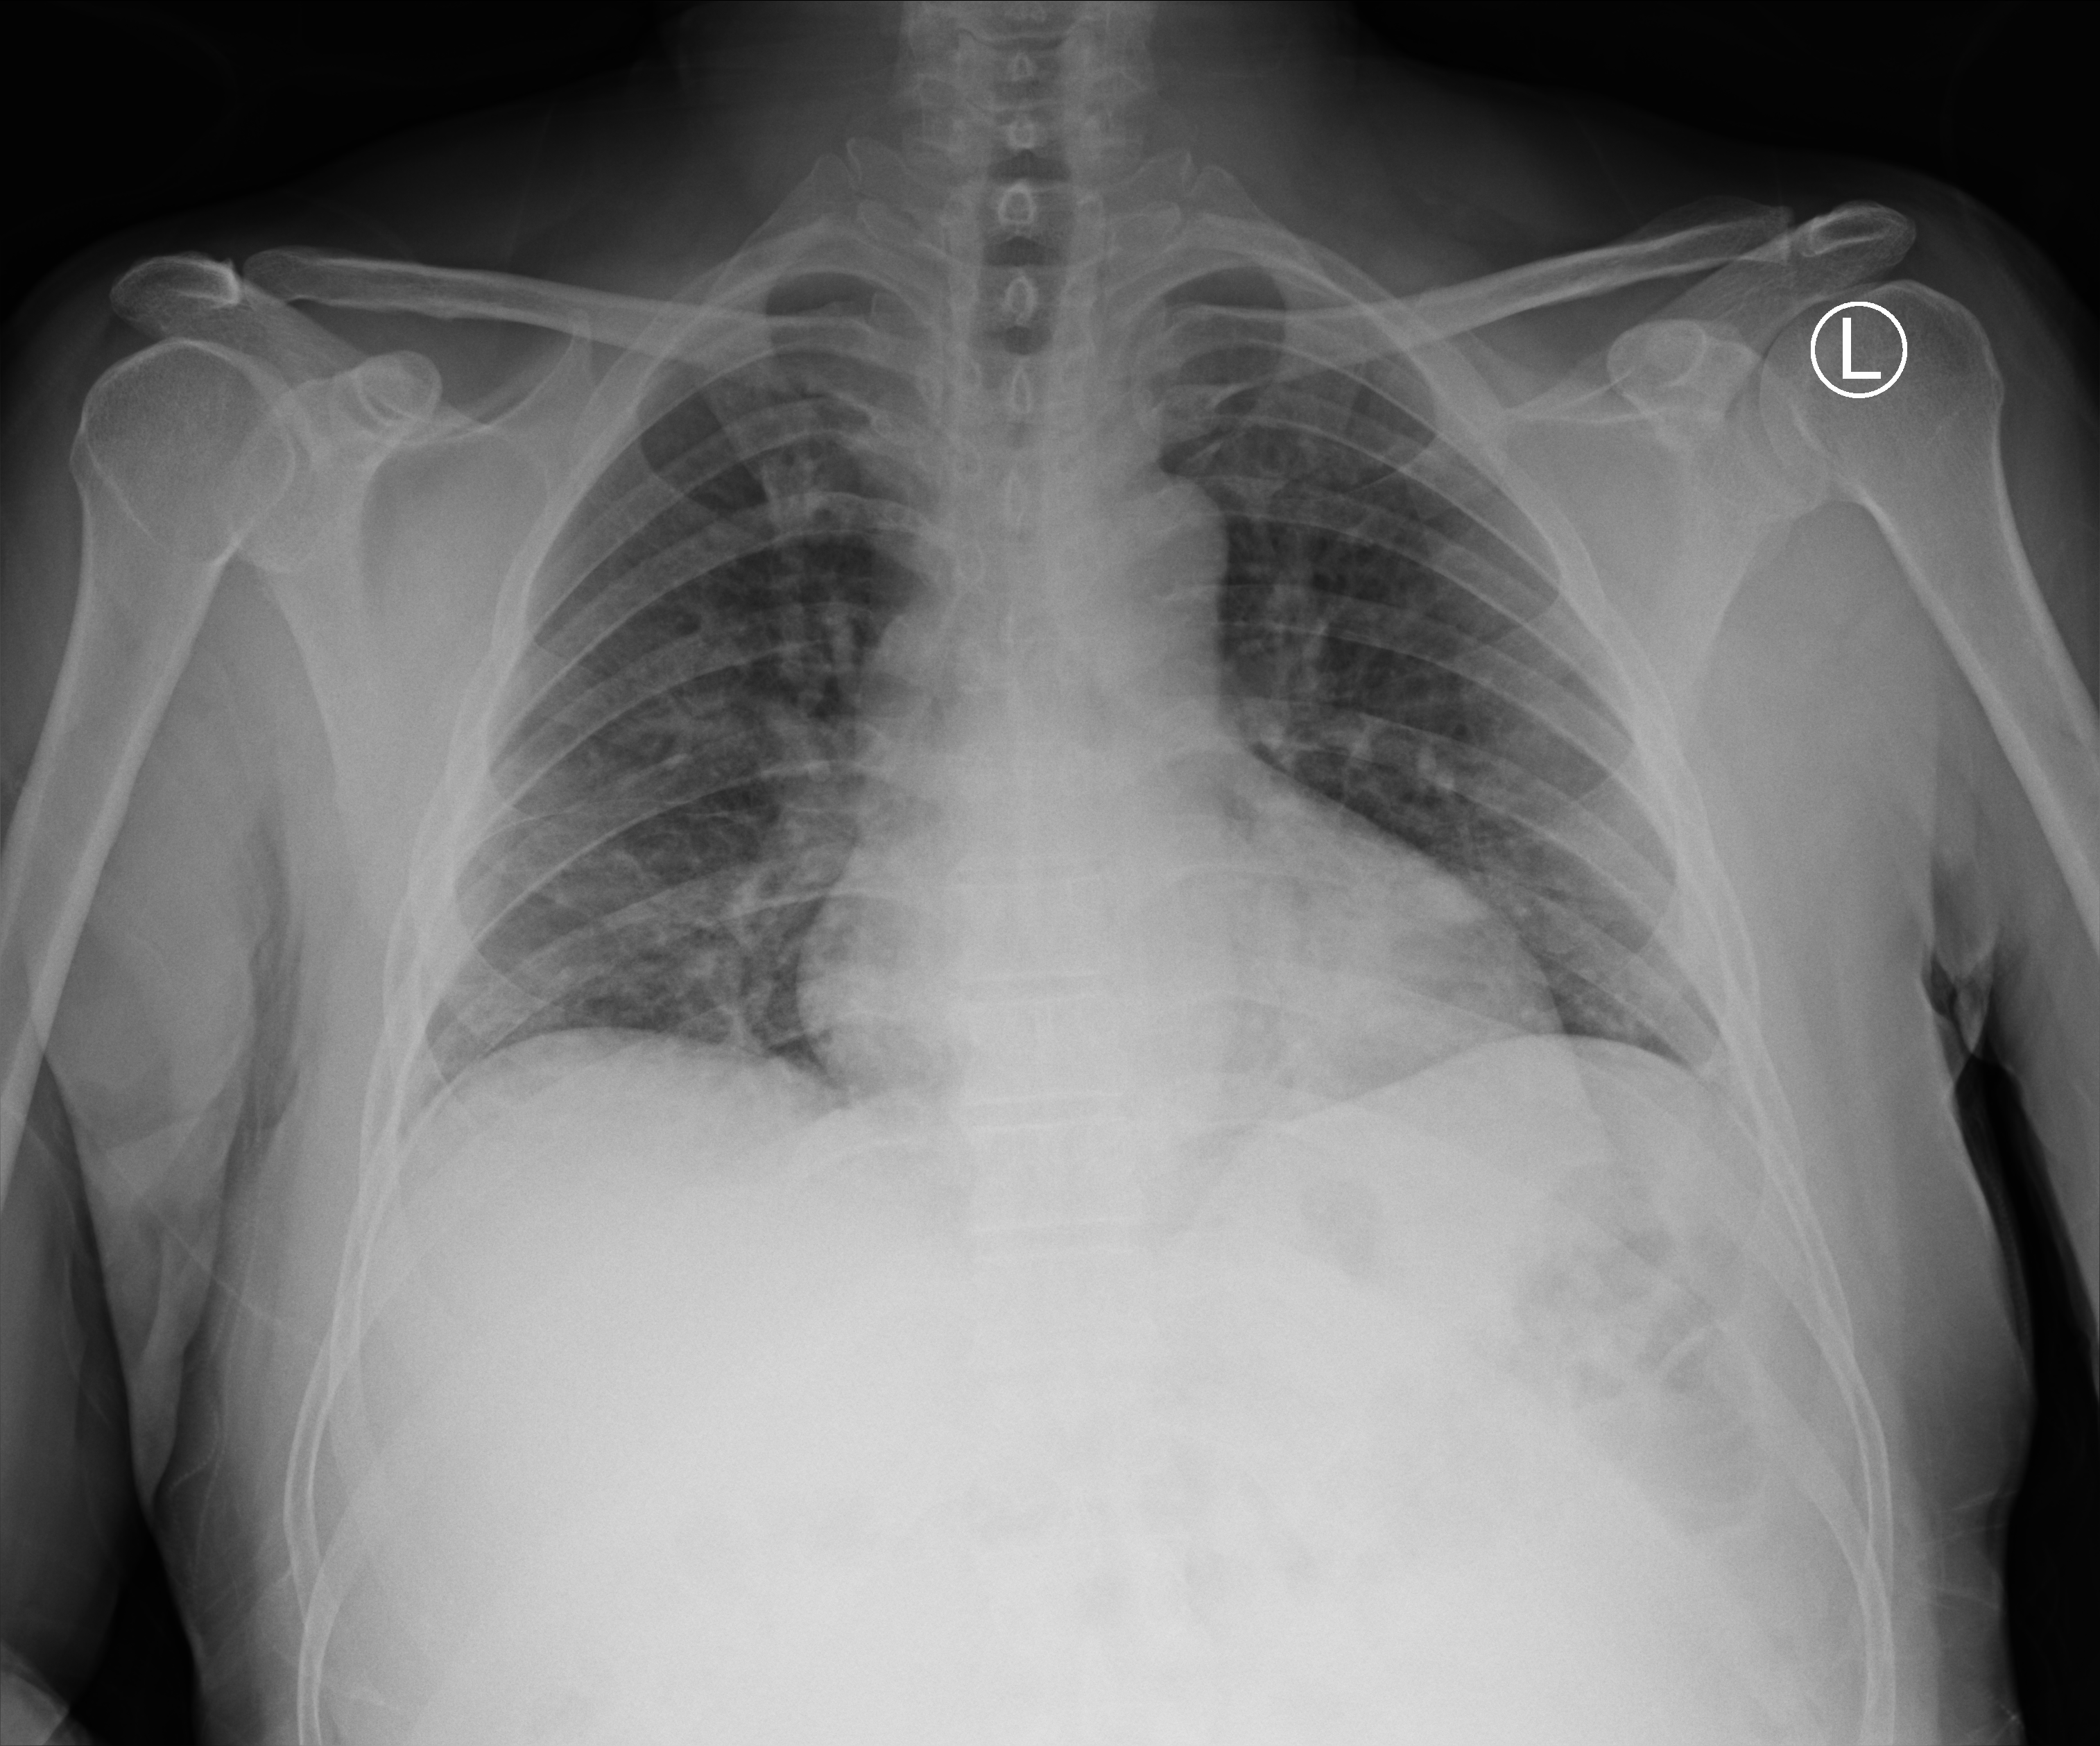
Frontal chest film.
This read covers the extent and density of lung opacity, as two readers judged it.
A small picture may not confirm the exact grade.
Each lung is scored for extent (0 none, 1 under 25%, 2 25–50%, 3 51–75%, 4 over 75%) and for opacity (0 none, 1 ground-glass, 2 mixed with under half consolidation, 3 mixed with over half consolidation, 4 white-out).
Reader 1: extent right 2, left 1 (total 3); opacity right 1, left 2 (total 3).
Reader 2: extent right 3, left 2 (total 5); opacity right 2, left 2 (total 4).